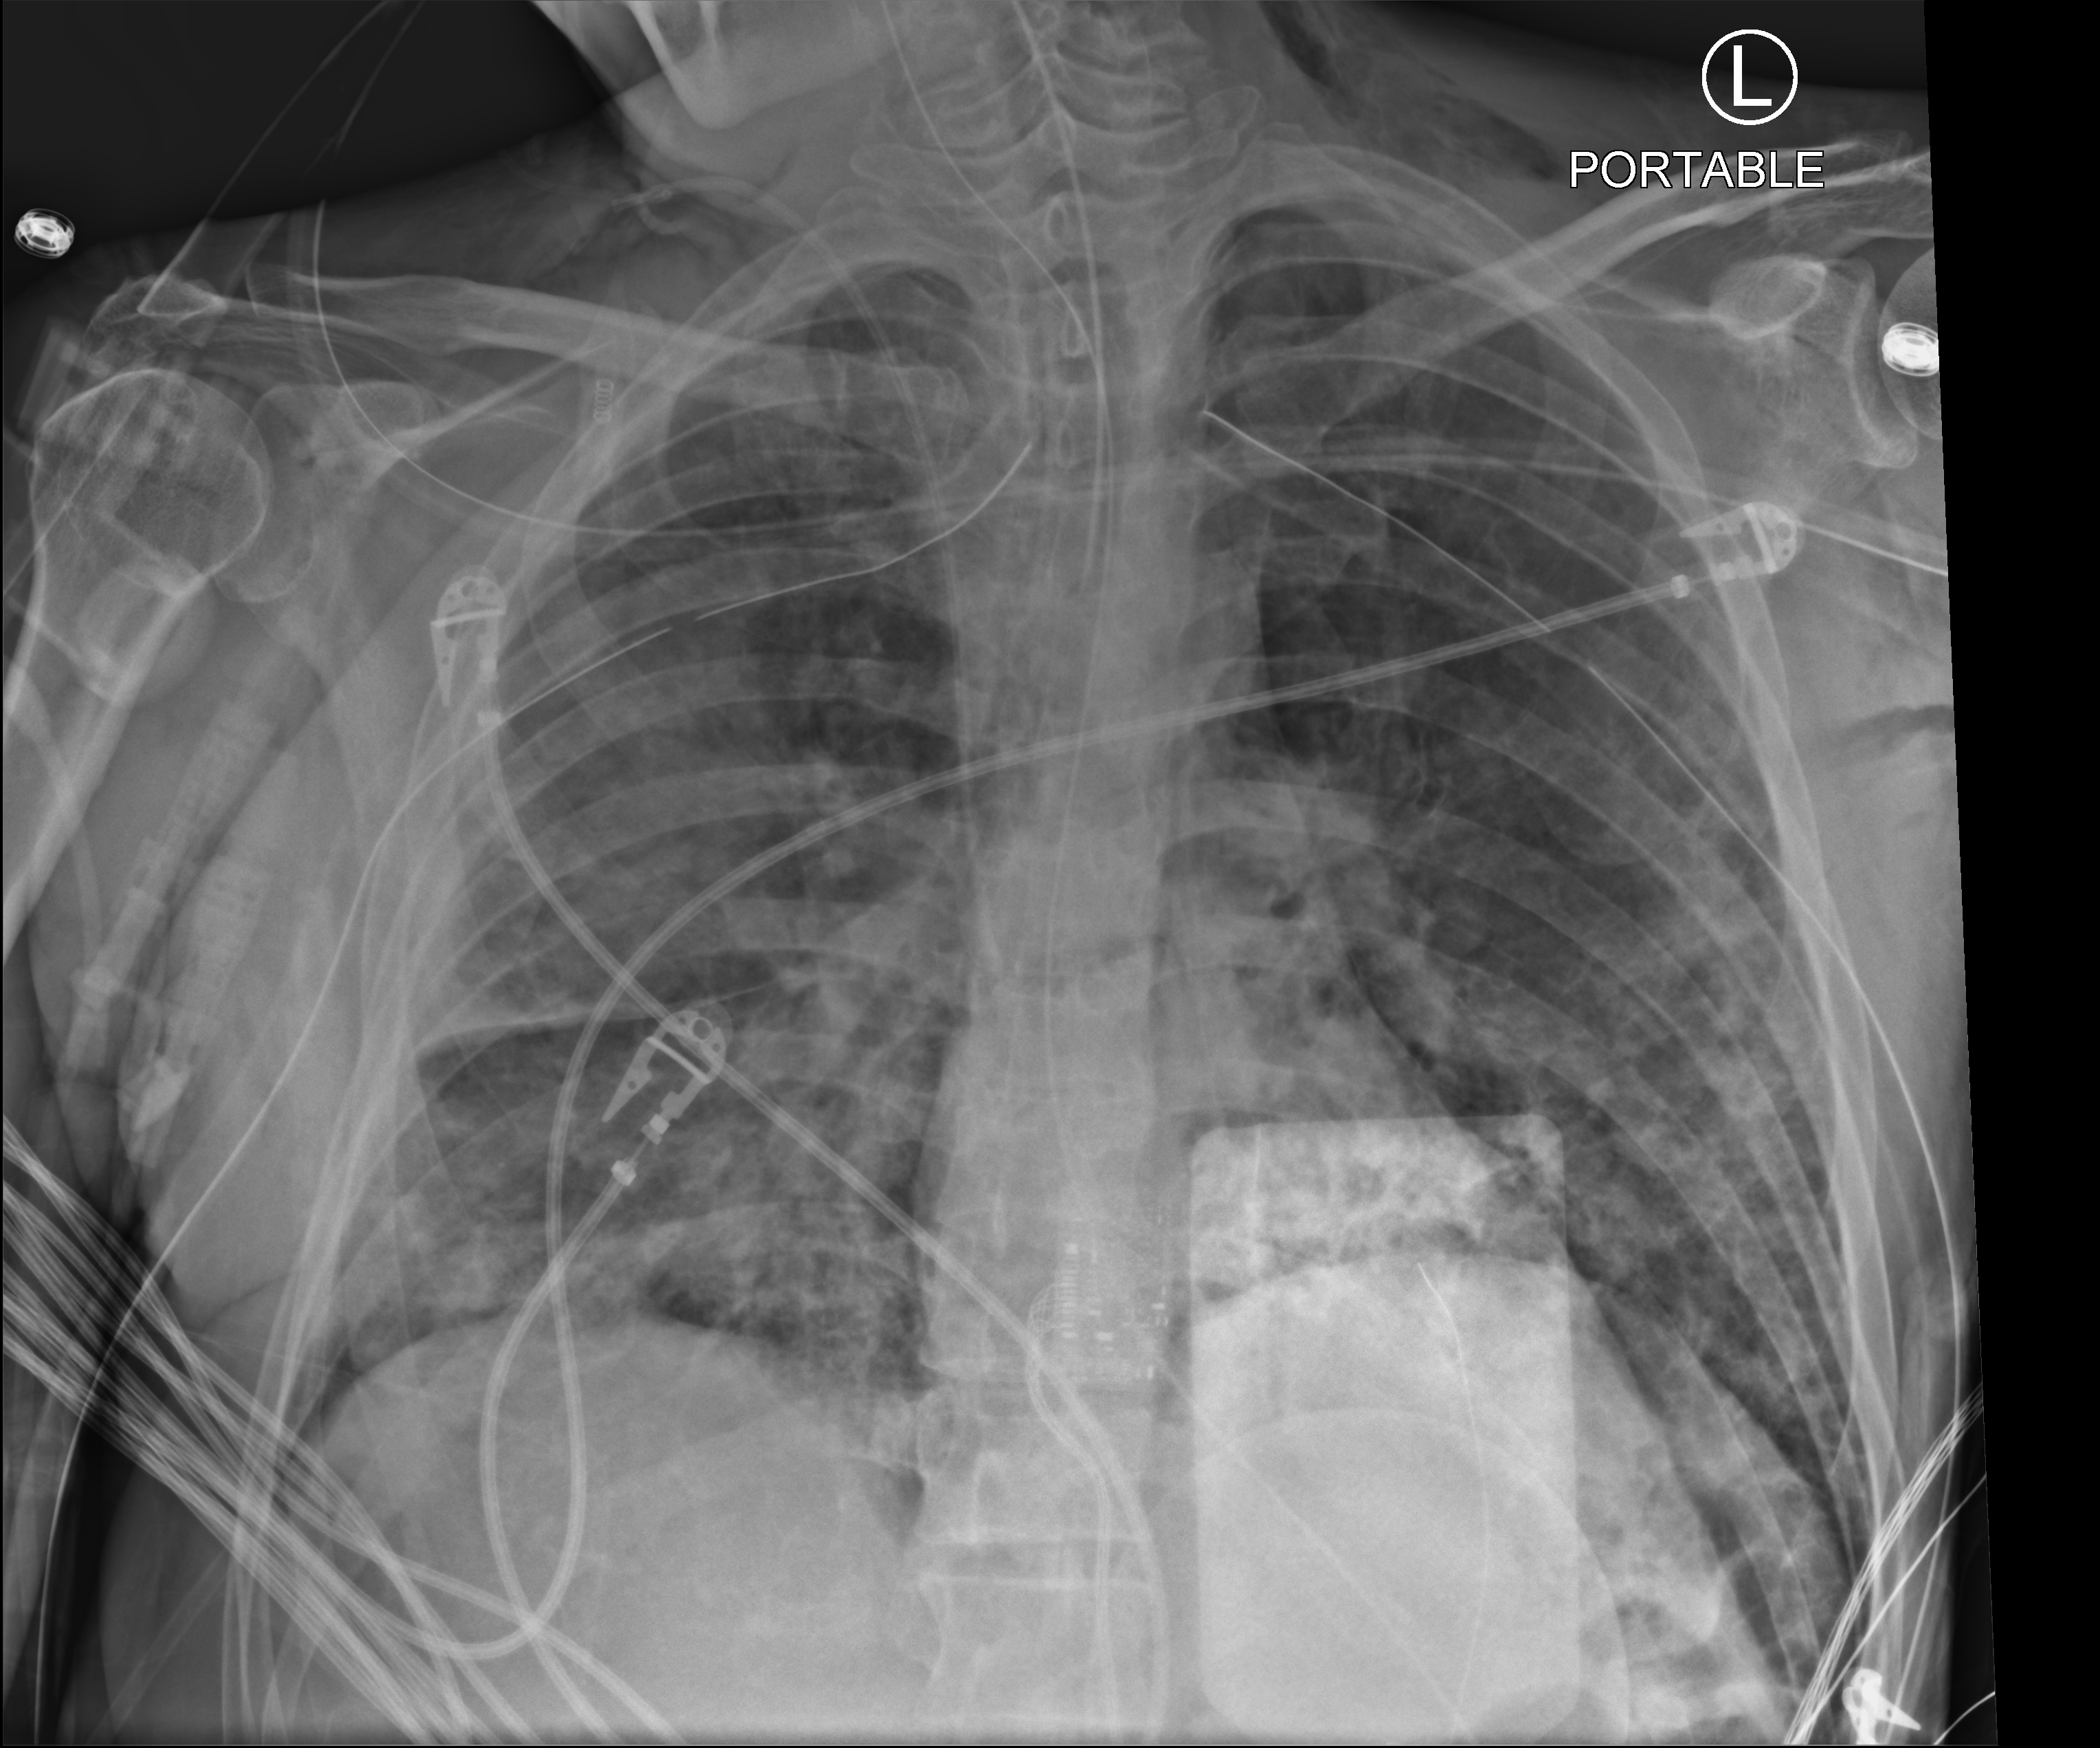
Chest X-ray, frontal view.
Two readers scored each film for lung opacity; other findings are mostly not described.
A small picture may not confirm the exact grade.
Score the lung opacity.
Right lung: one reader saw ground-glass opacity, involving 51–75%; the other saw mixed opacity, mostly ground-glass, involving 51–75%. Left lung: one reader saw ground-glass opacity, involving 51–75%; the other saw mixed opacity, mostly ground-glass, involving 51–75%.